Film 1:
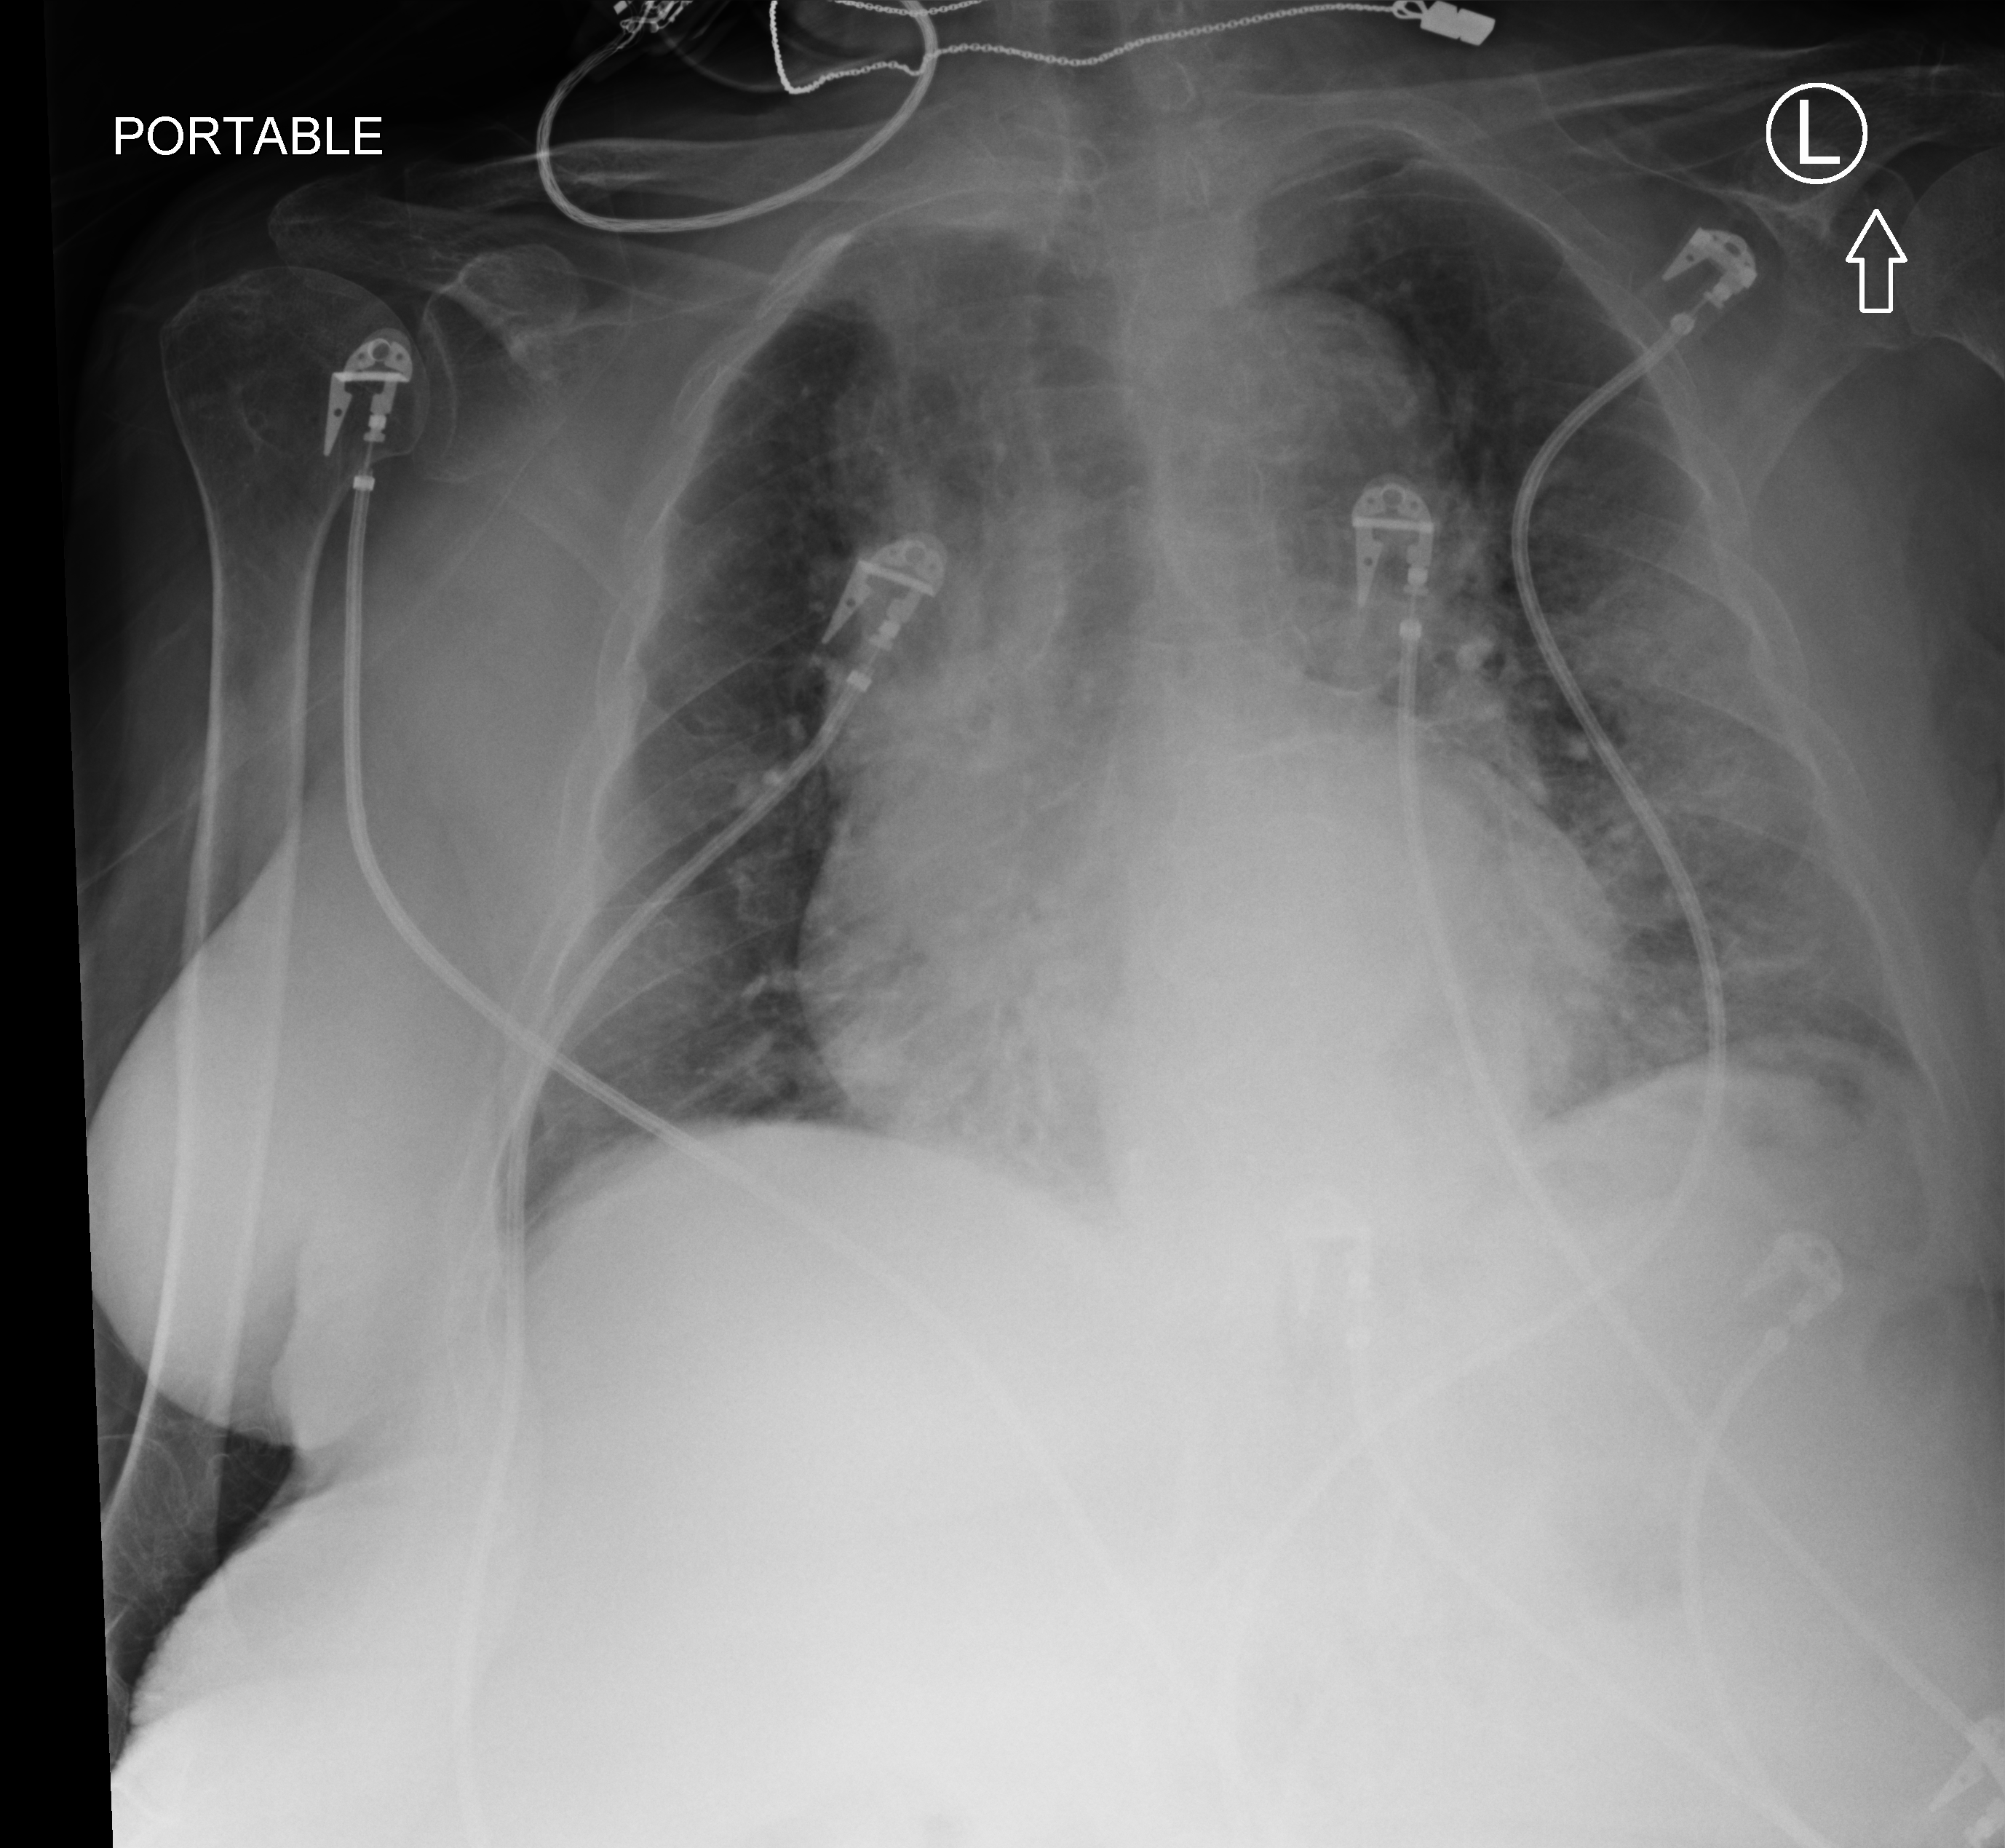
Chest X-ray, frontal view.
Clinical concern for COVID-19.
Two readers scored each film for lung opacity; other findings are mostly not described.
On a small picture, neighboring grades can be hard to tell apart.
Right lung: clear to one reader; ground-glass opacity involving under 25% to the other. Left lung: ground-glass opacity, involving 25–50%.
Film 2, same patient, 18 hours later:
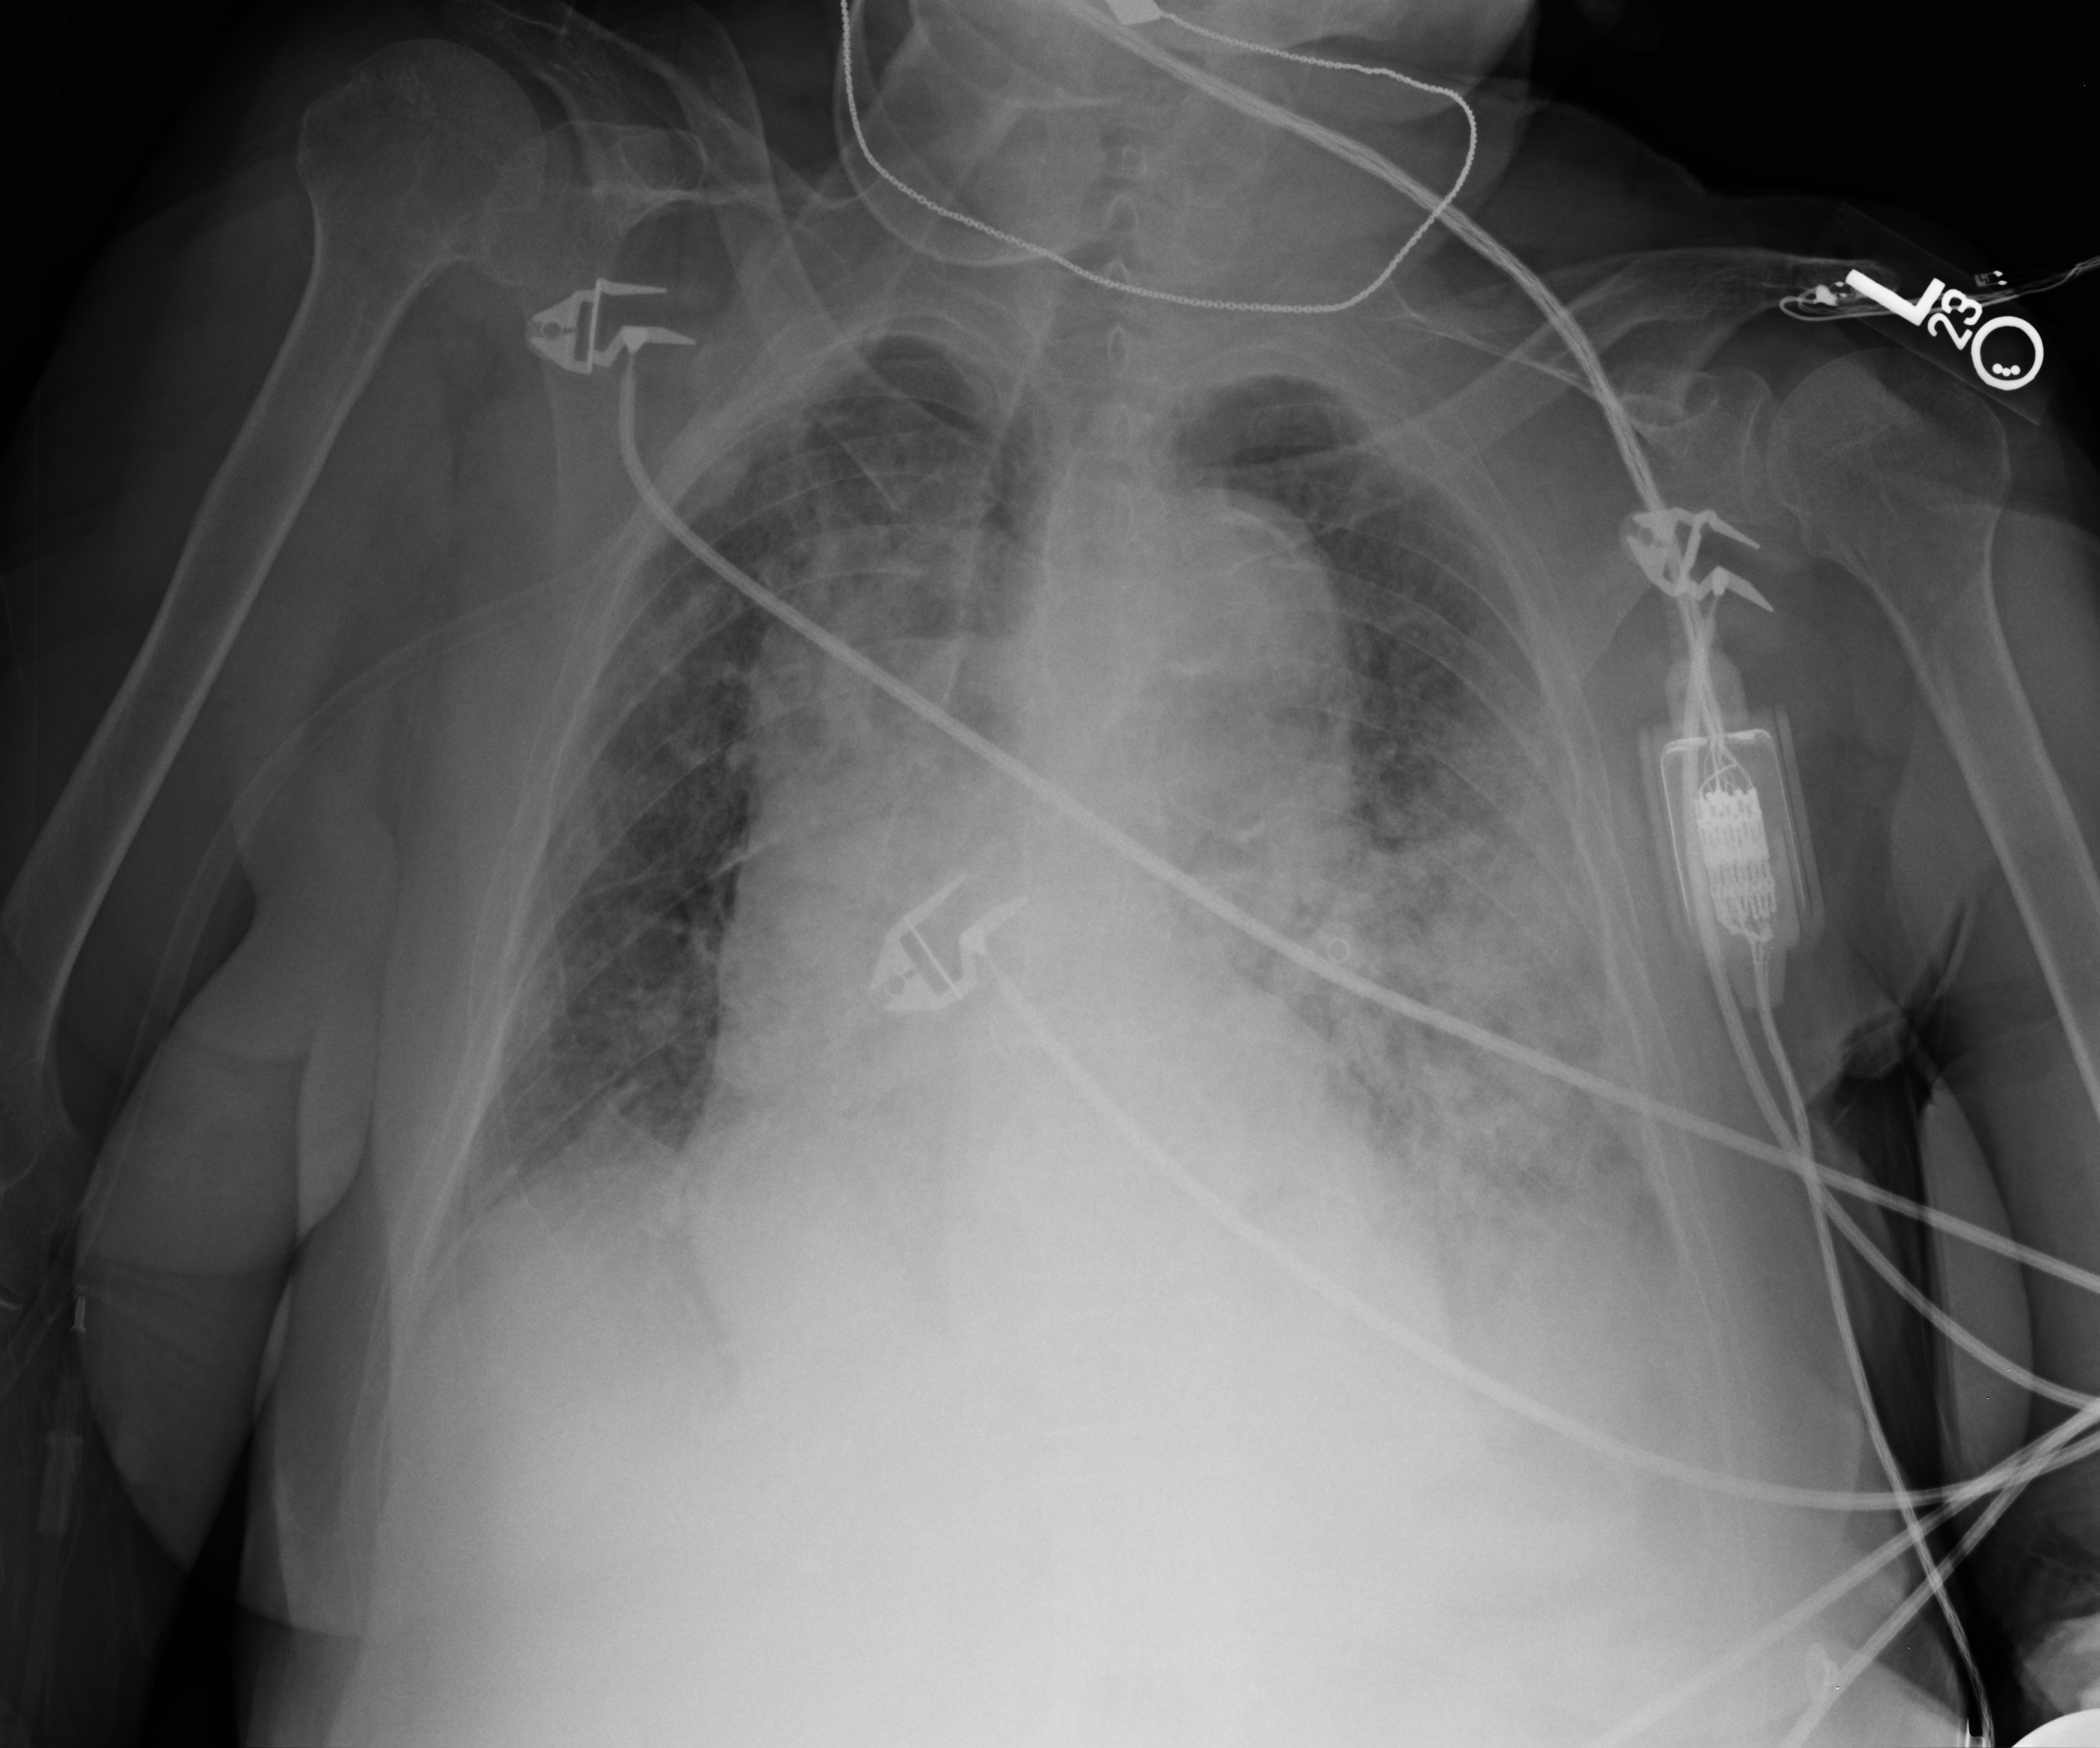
Right lung: ground-glass opacity, involving under 25%. Left lung: mixed opacity, mostly consolidation, involving 51–75%.
From the first film to the last, mean total extent rose from 2.5 to 4 of 8.